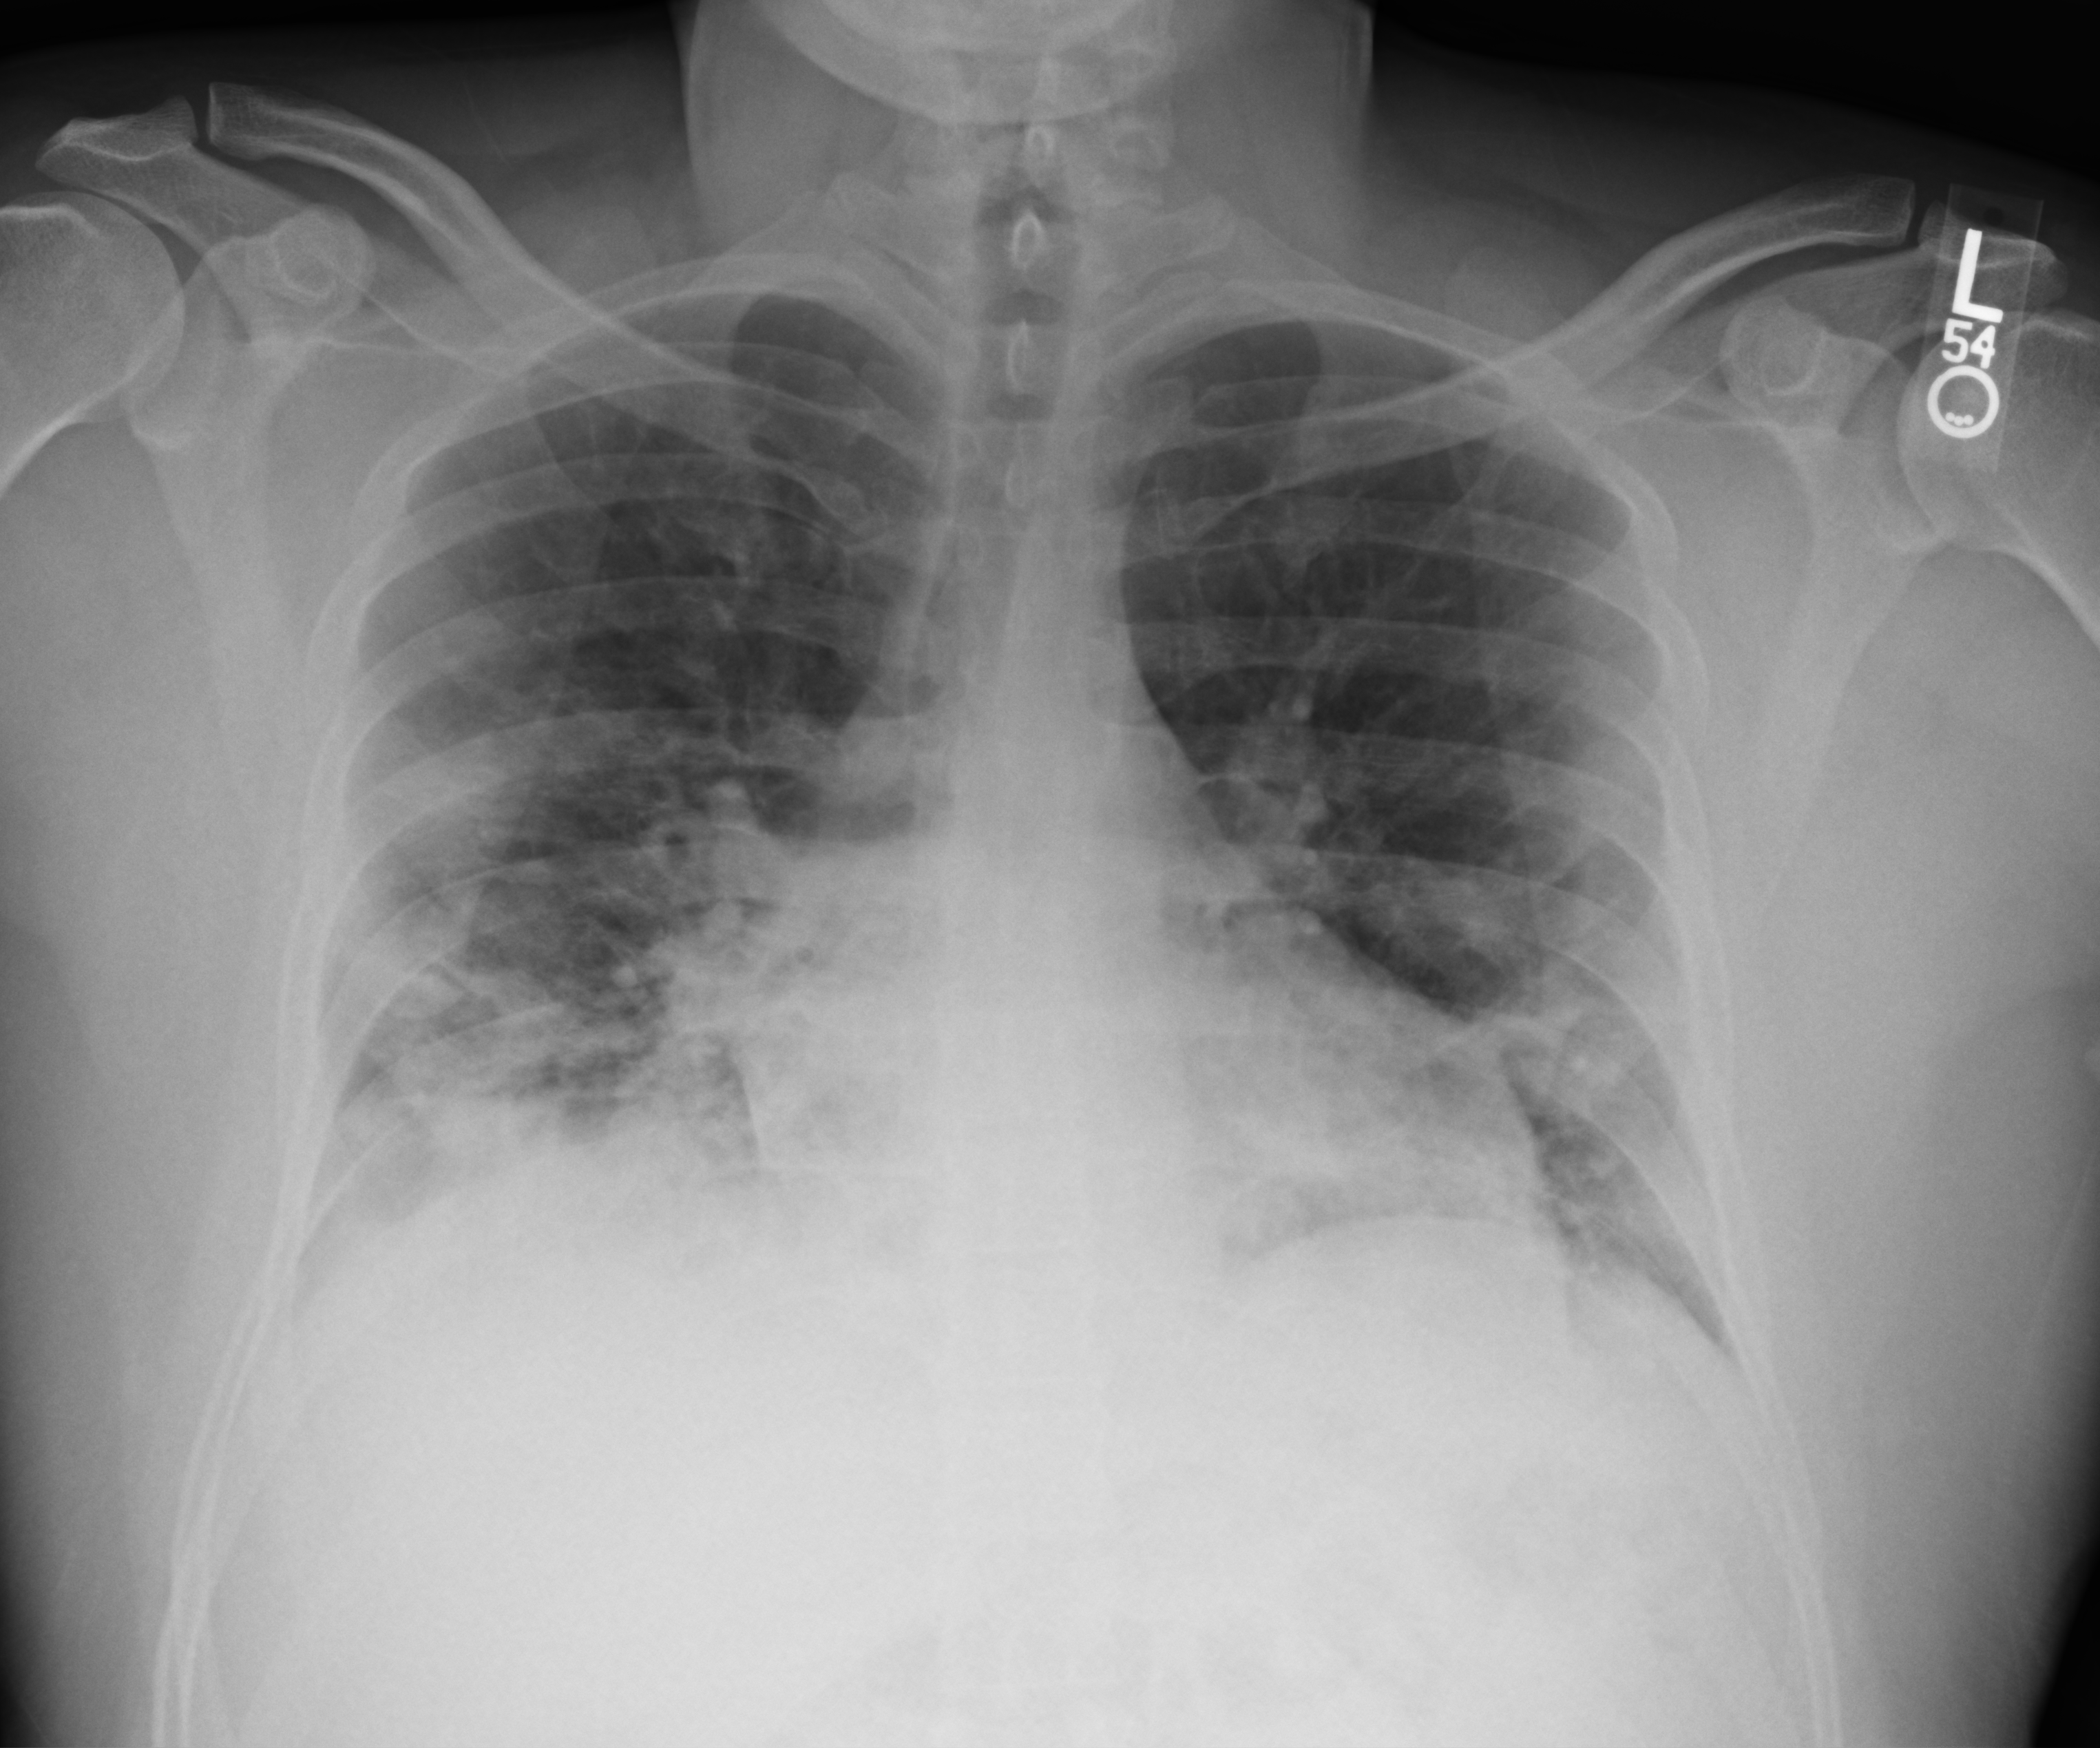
Chest X-ray, frontal view.
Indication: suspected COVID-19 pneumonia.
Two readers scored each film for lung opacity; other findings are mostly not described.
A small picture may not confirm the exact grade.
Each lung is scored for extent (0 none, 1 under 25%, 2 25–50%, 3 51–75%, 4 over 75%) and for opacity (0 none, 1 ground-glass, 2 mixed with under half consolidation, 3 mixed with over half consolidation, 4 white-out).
Reader 1: extent right 2, left 1 (total 3); opacity right 2, left 2 (total 4).
Reader 2: extent right 2, left 2 (total 4); opacity right 2, left 2 (total 4).